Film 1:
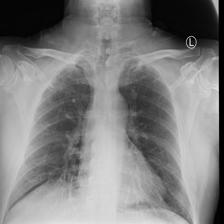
Chest X-ray, frontal view.
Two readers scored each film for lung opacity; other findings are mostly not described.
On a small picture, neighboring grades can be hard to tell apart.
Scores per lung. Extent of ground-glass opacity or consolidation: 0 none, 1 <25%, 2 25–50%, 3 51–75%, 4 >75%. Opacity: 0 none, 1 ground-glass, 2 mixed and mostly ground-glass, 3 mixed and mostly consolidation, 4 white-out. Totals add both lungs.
{"reads": [{"right_extent": 0, "right_opacity": 0, "left_extent": 0, "left_opacity": 0}, {"right_extent": 0, "right_opacity": 0, "left_extent": 0, "left_opacity": 0}]}
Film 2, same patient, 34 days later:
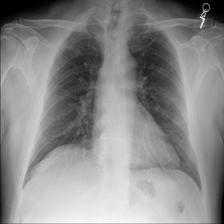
{"reads": [{"right_extent": 0, "right_opacity": 0, "left_extent": 0, "left_opacity": 0}, {"right_extent": 0, "right_opacity": 0, "left_extent": 0, "left_opacity": 0}]}
The first and last films have the same mean total extent, 0 of 8.